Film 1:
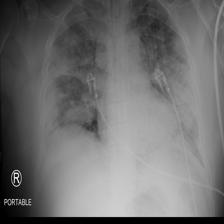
Frontal chest film.
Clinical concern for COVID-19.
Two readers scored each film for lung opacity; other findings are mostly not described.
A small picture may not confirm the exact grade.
Right lung: mixed opacity, mostly consolidation, involving over 75%. Left lung: mixed opacity, mostly consolidation, involving over 75%.
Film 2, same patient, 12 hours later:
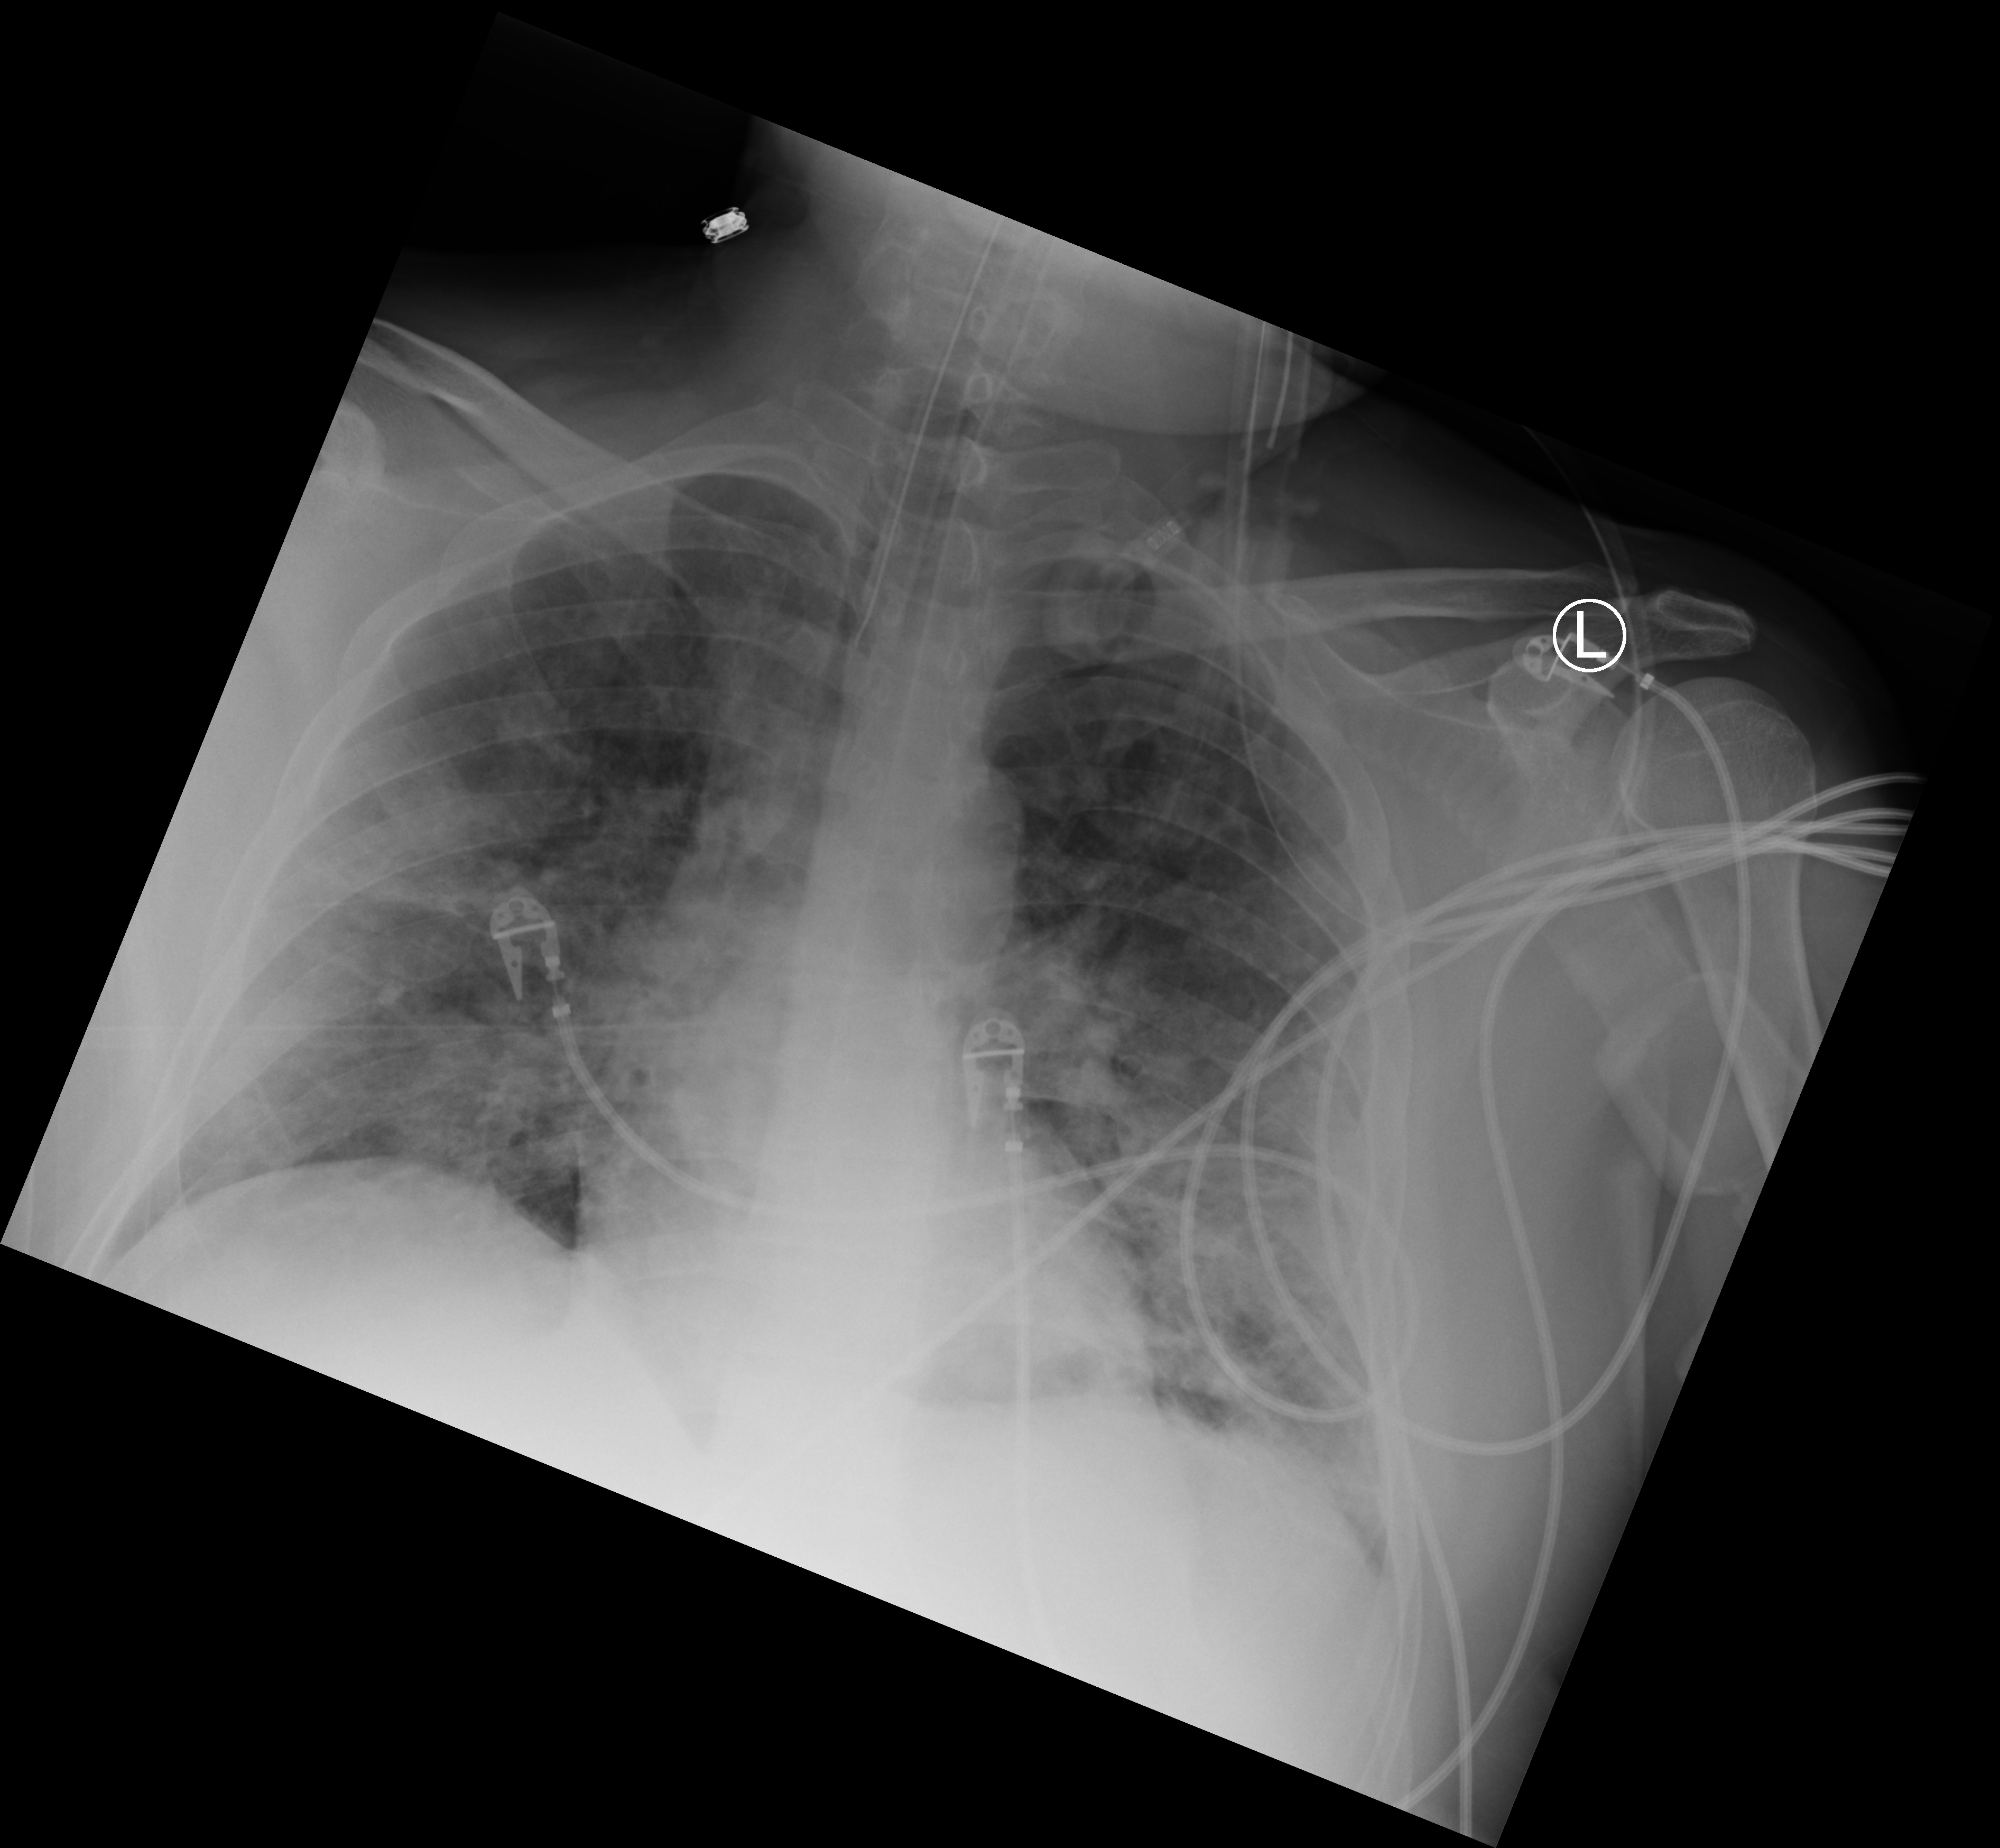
Right lung: mixed opacity, mostly consolidation, involving 51–75%. Left lung: mixed opacity, mostly consolidation, involving 51–75%.
From the first film to the last, mean total extent fell from 8 to 6 of 8.